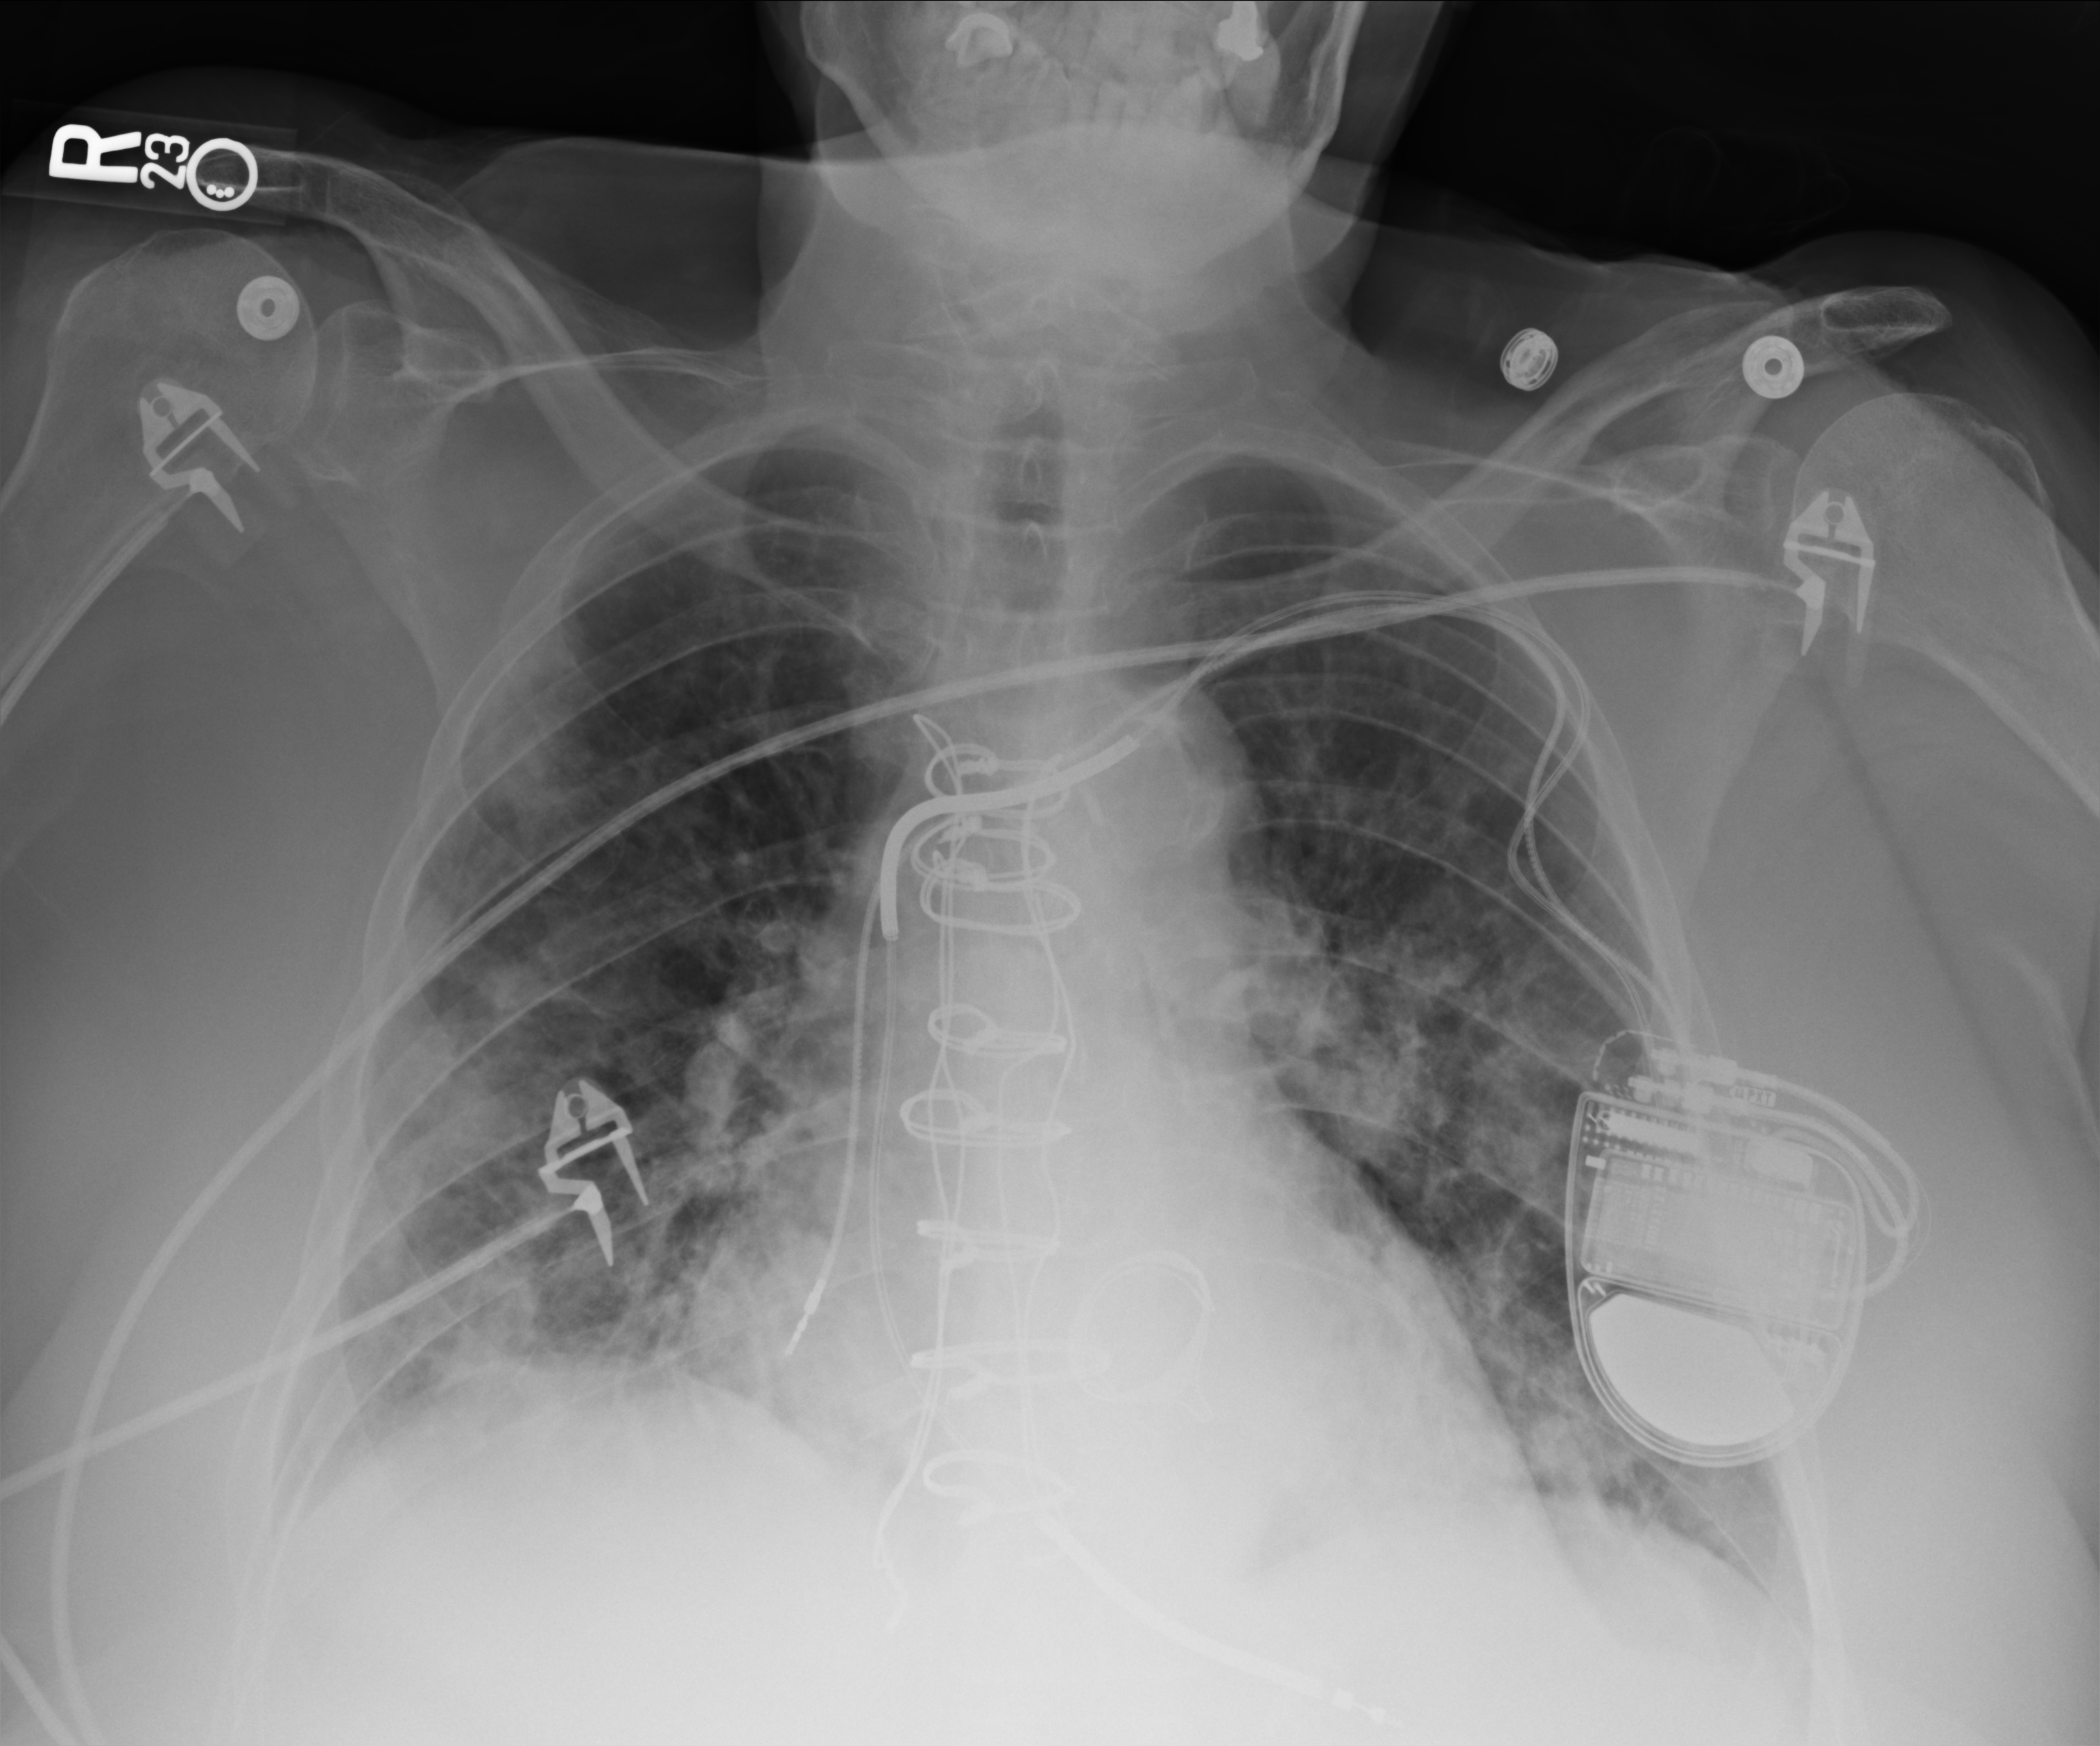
Chest X-ray, frontal view.
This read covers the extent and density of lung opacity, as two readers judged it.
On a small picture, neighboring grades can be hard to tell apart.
Right lung: one reader saw mixed opacity, mostly ground-glass, involving 51–75%; the other saw mixed opacity, mostly consolidation, involving 51–75%. Left lung: one reader saw mixed opacity, mostly ground-glass, involving 51–75%; the other saw mixed opacity, mostly consolidation, involving 51–75%.